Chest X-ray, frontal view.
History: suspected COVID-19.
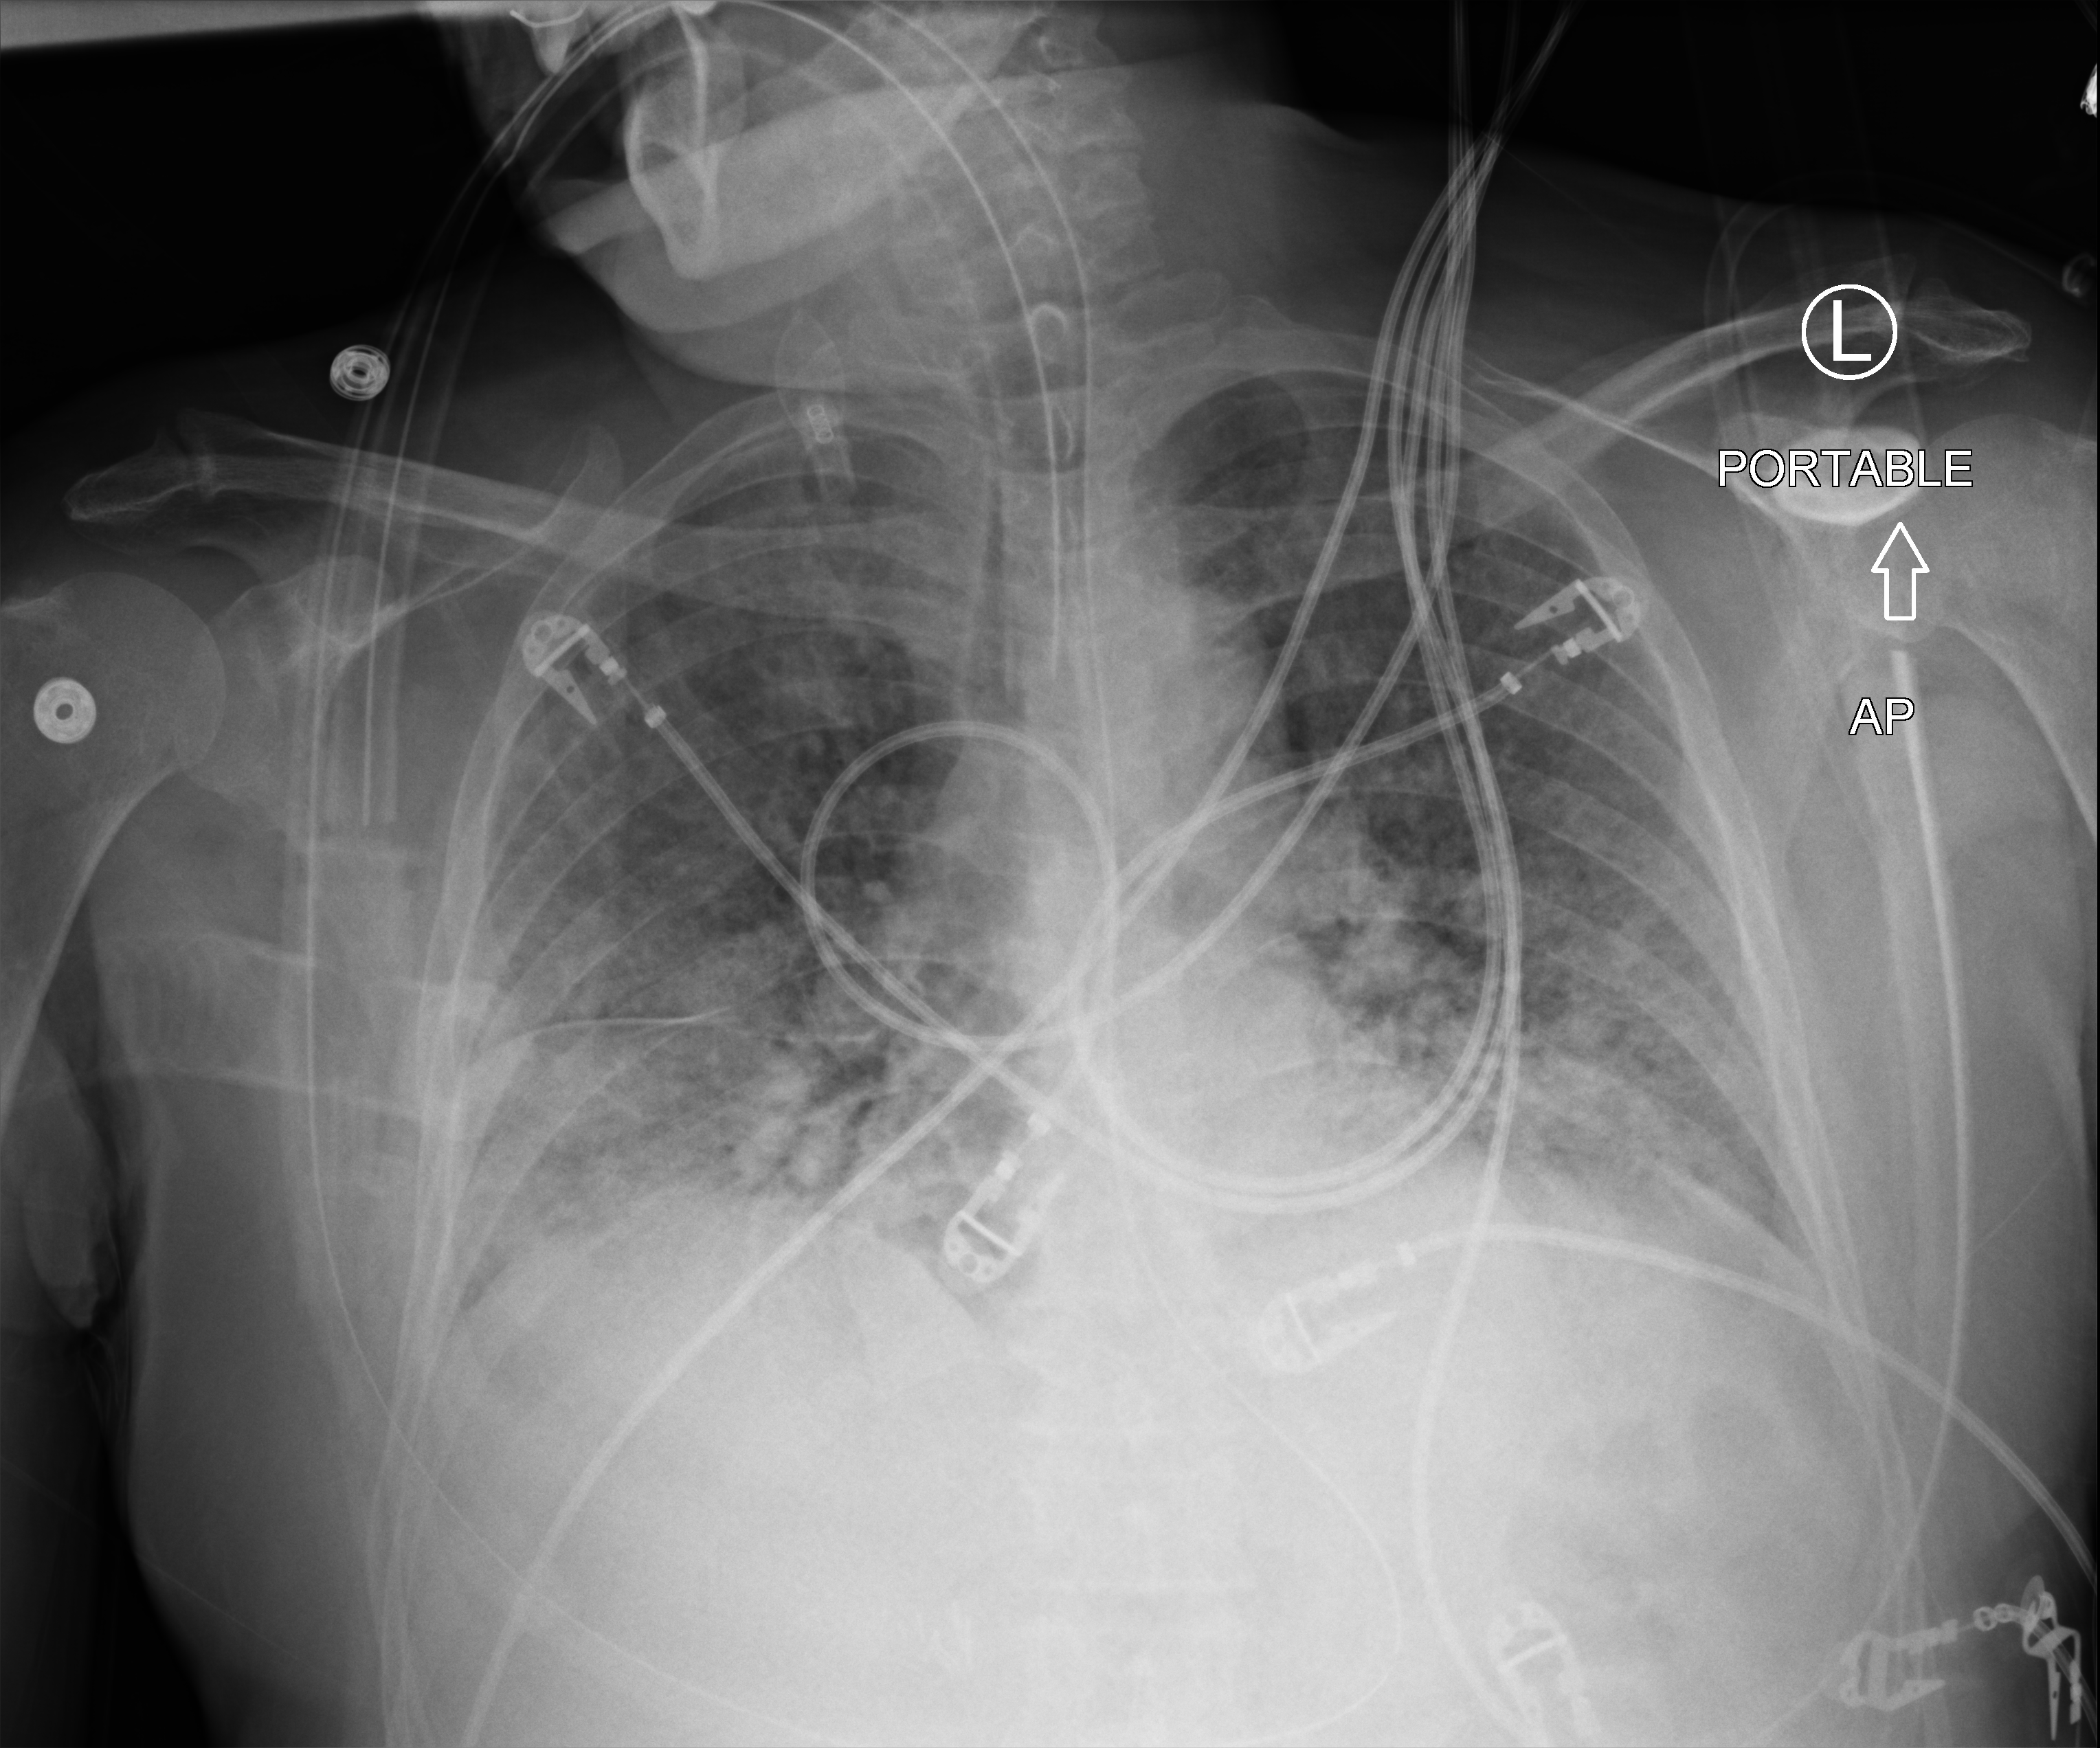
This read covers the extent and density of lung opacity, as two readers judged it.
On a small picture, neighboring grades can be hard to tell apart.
Right lung: mixed opacity, mostly ground-glass, involving 25–75% (readers differ). Left lung: mixed opacity, mostly ground-glass, involving 25–75% (readers differ).